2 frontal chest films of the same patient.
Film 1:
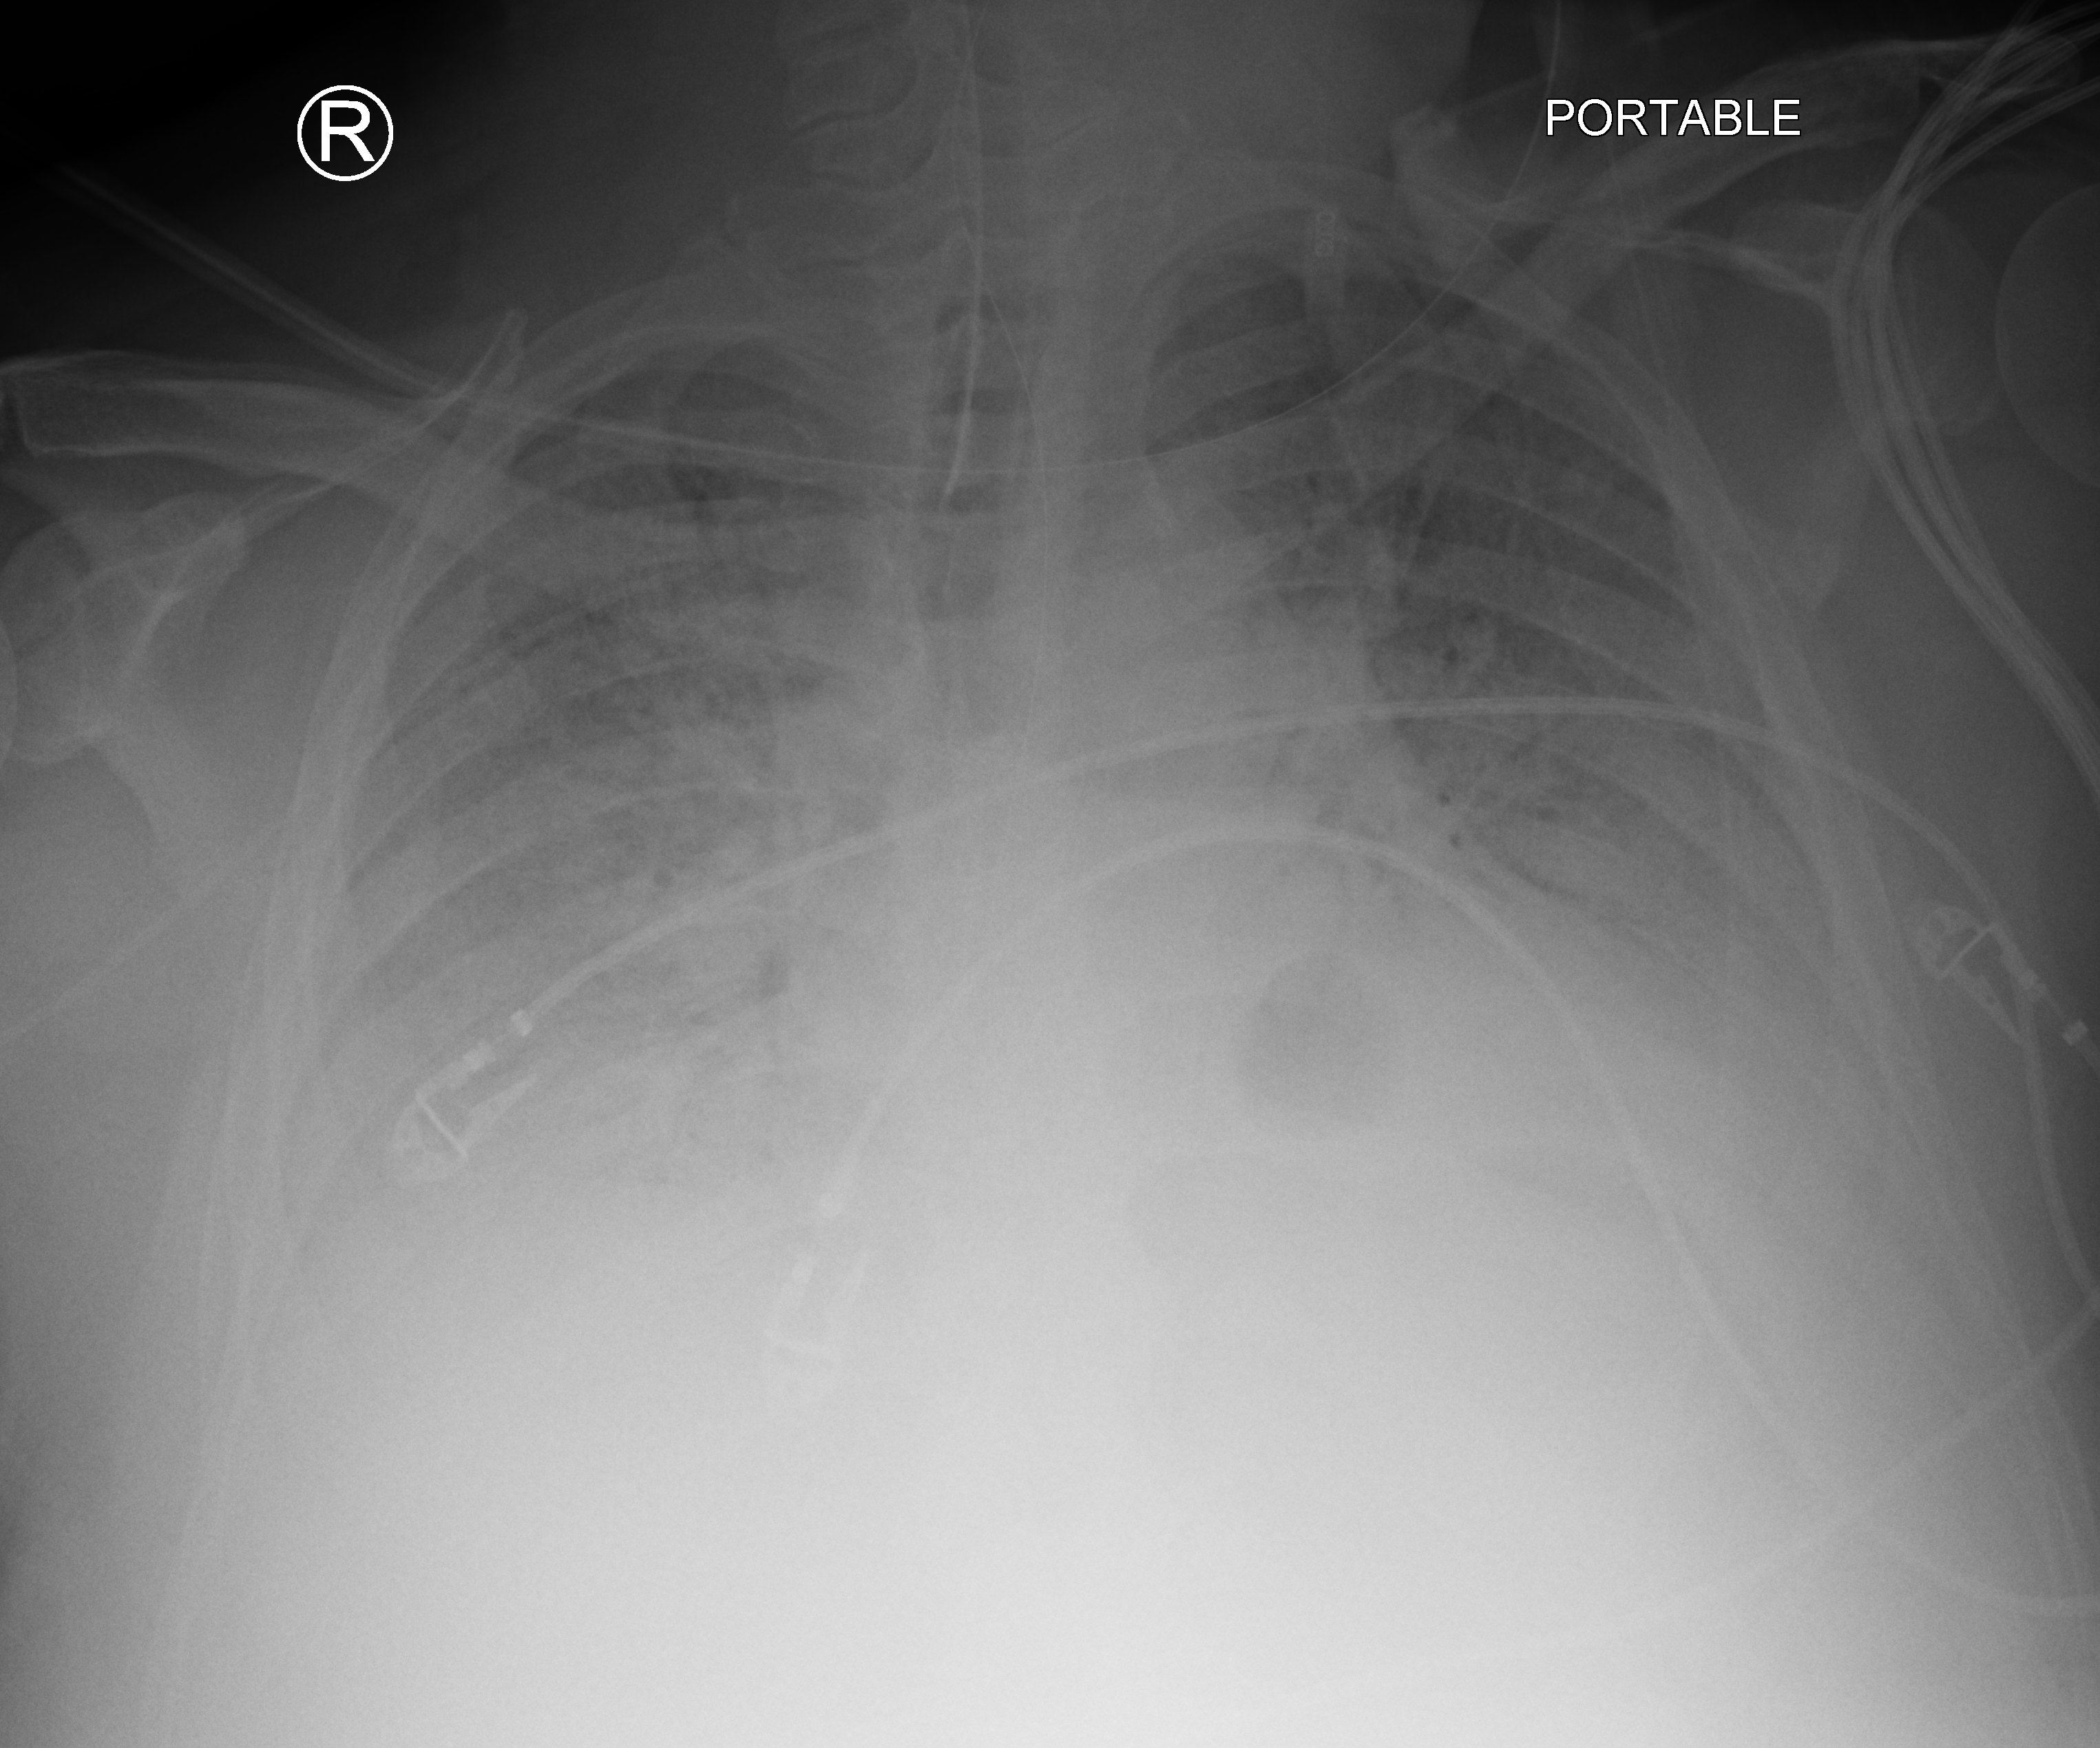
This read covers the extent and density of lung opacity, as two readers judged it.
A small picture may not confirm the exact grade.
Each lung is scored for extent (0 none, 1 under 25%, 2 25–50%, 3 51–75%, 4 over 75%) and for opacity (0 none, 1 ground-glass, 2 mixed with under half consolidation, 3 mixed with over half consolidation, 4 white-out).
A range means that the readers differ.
Right lung extent 4, opacity 4; left lung extent 4, opacity 4. Mean totals: extent 8 of 8, opacity 8 of 8.
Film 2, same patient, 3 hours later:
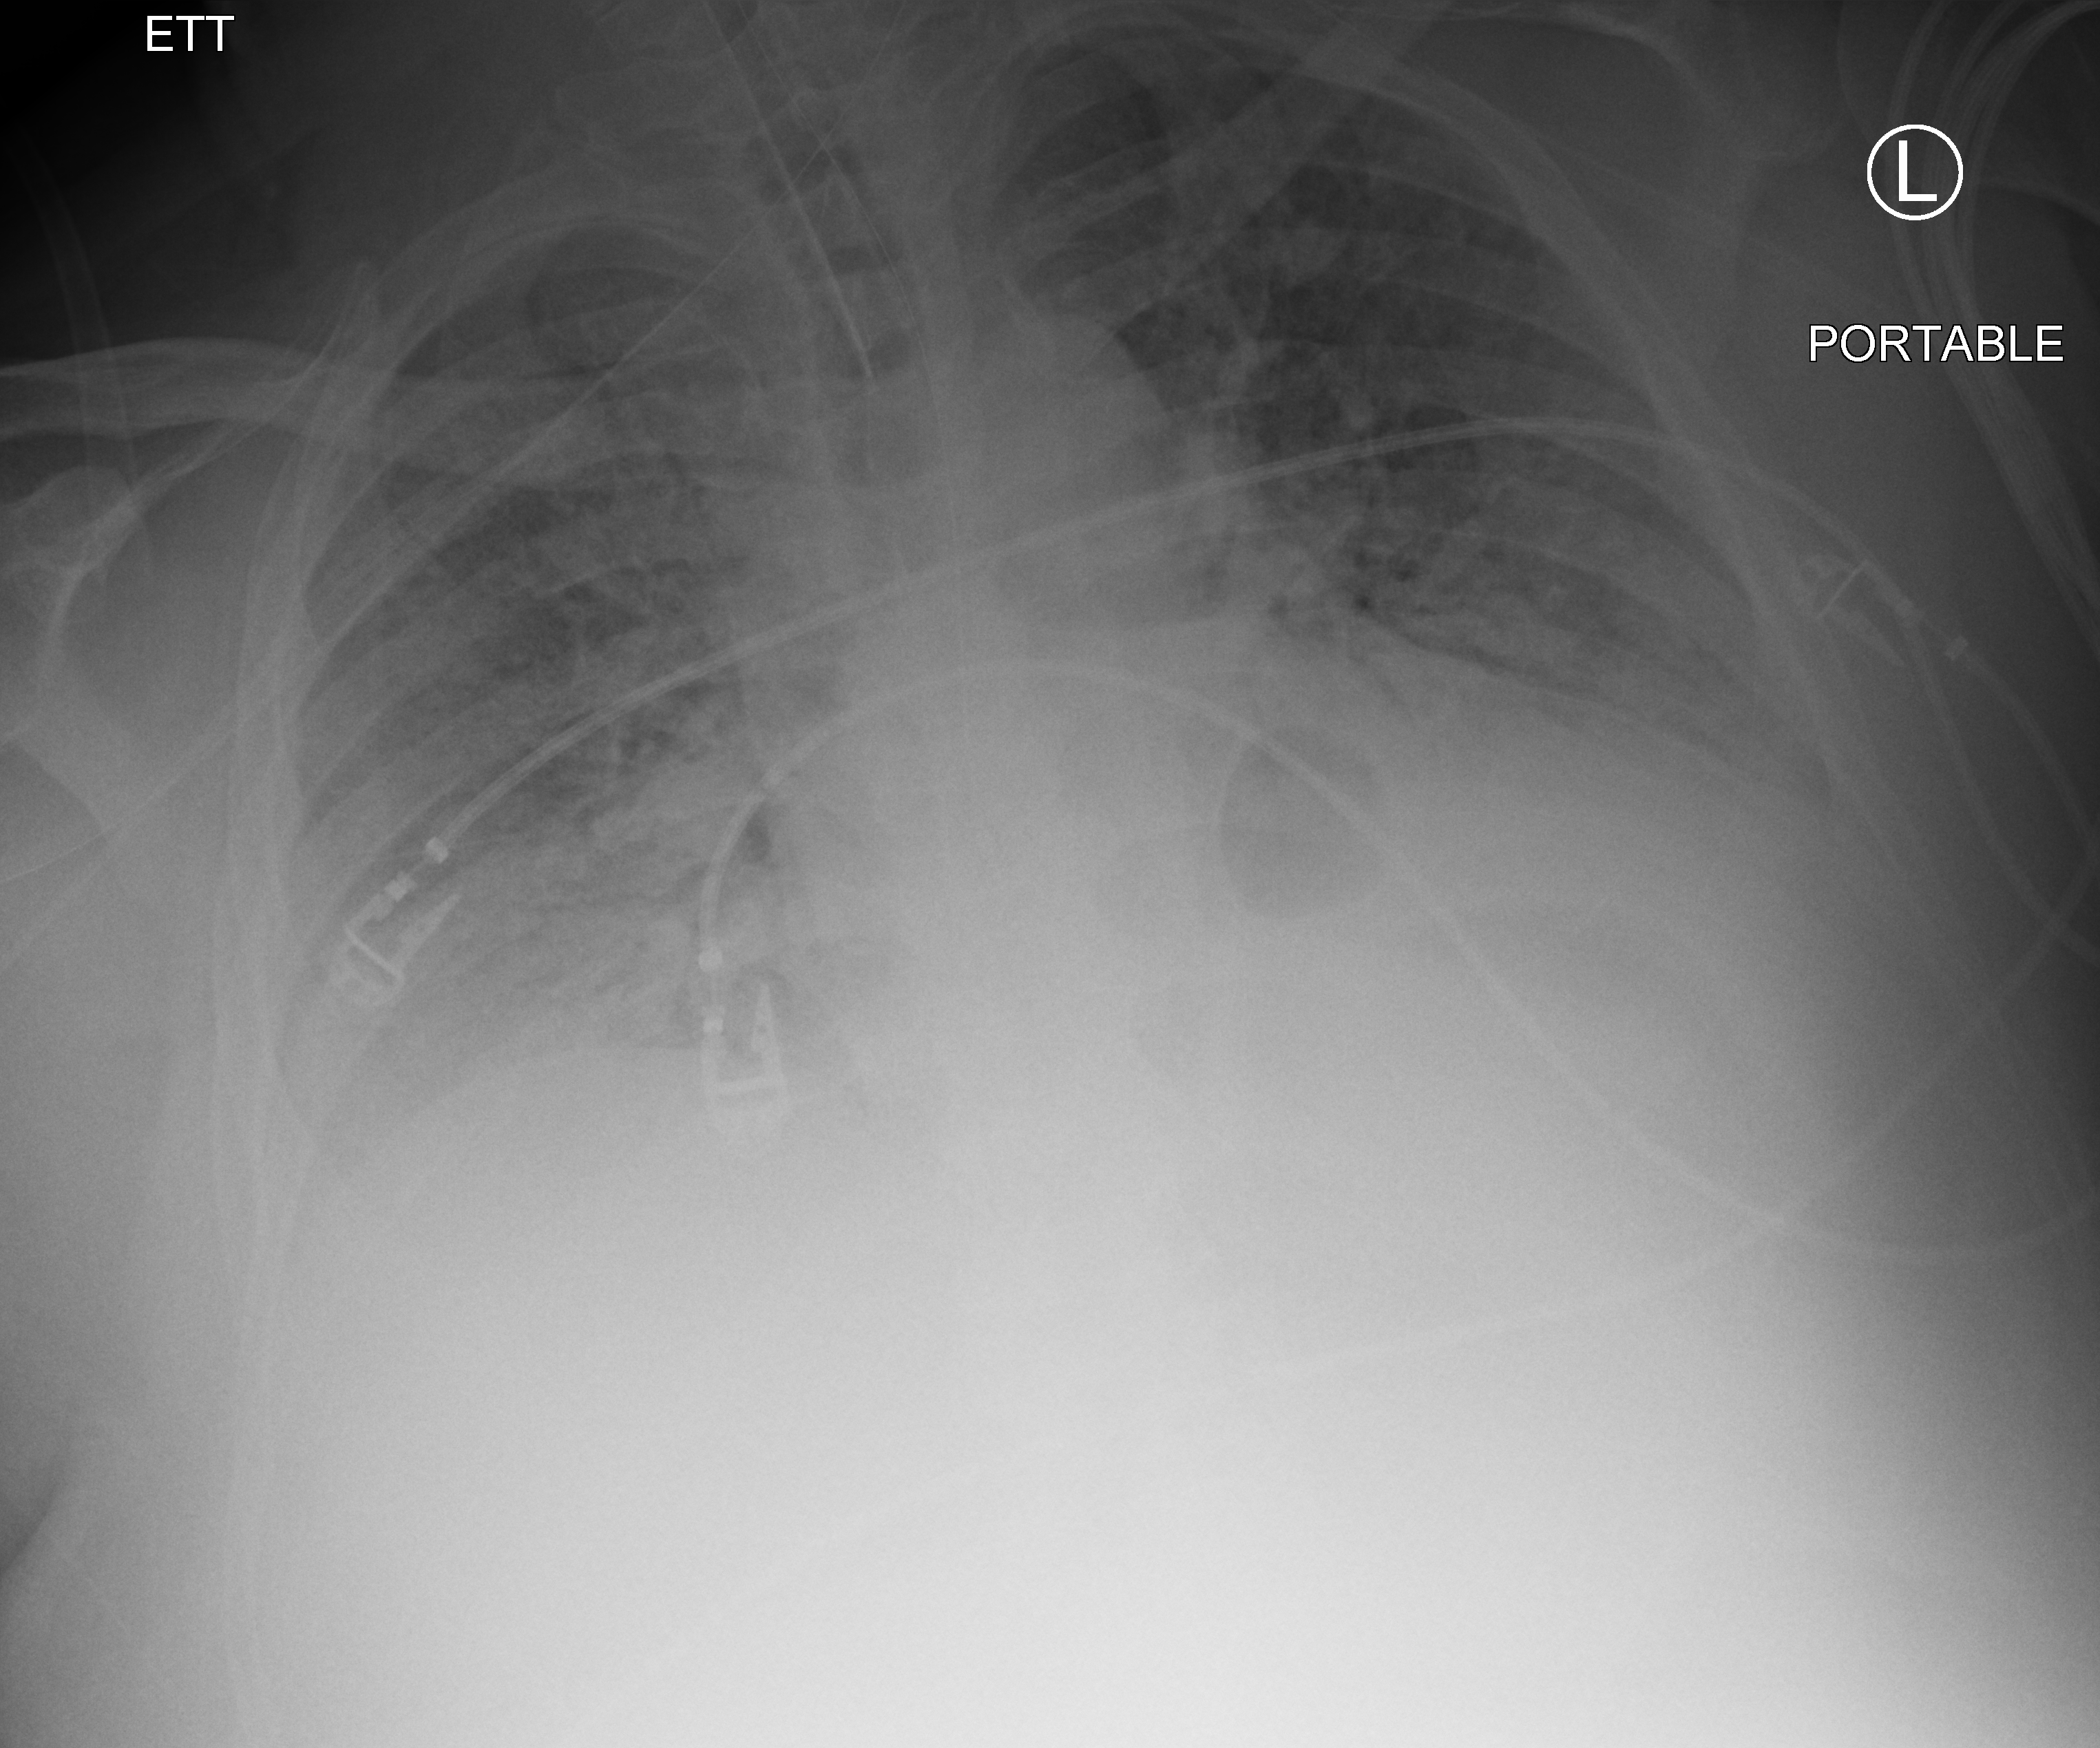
Right lung extent 4, opacity 4; left lung extent 4, opacity 4. Mean totals: extent 8 of 8, opacity 8 of 8.
Mean total extent is 8 of 8 on both the first and the last film.